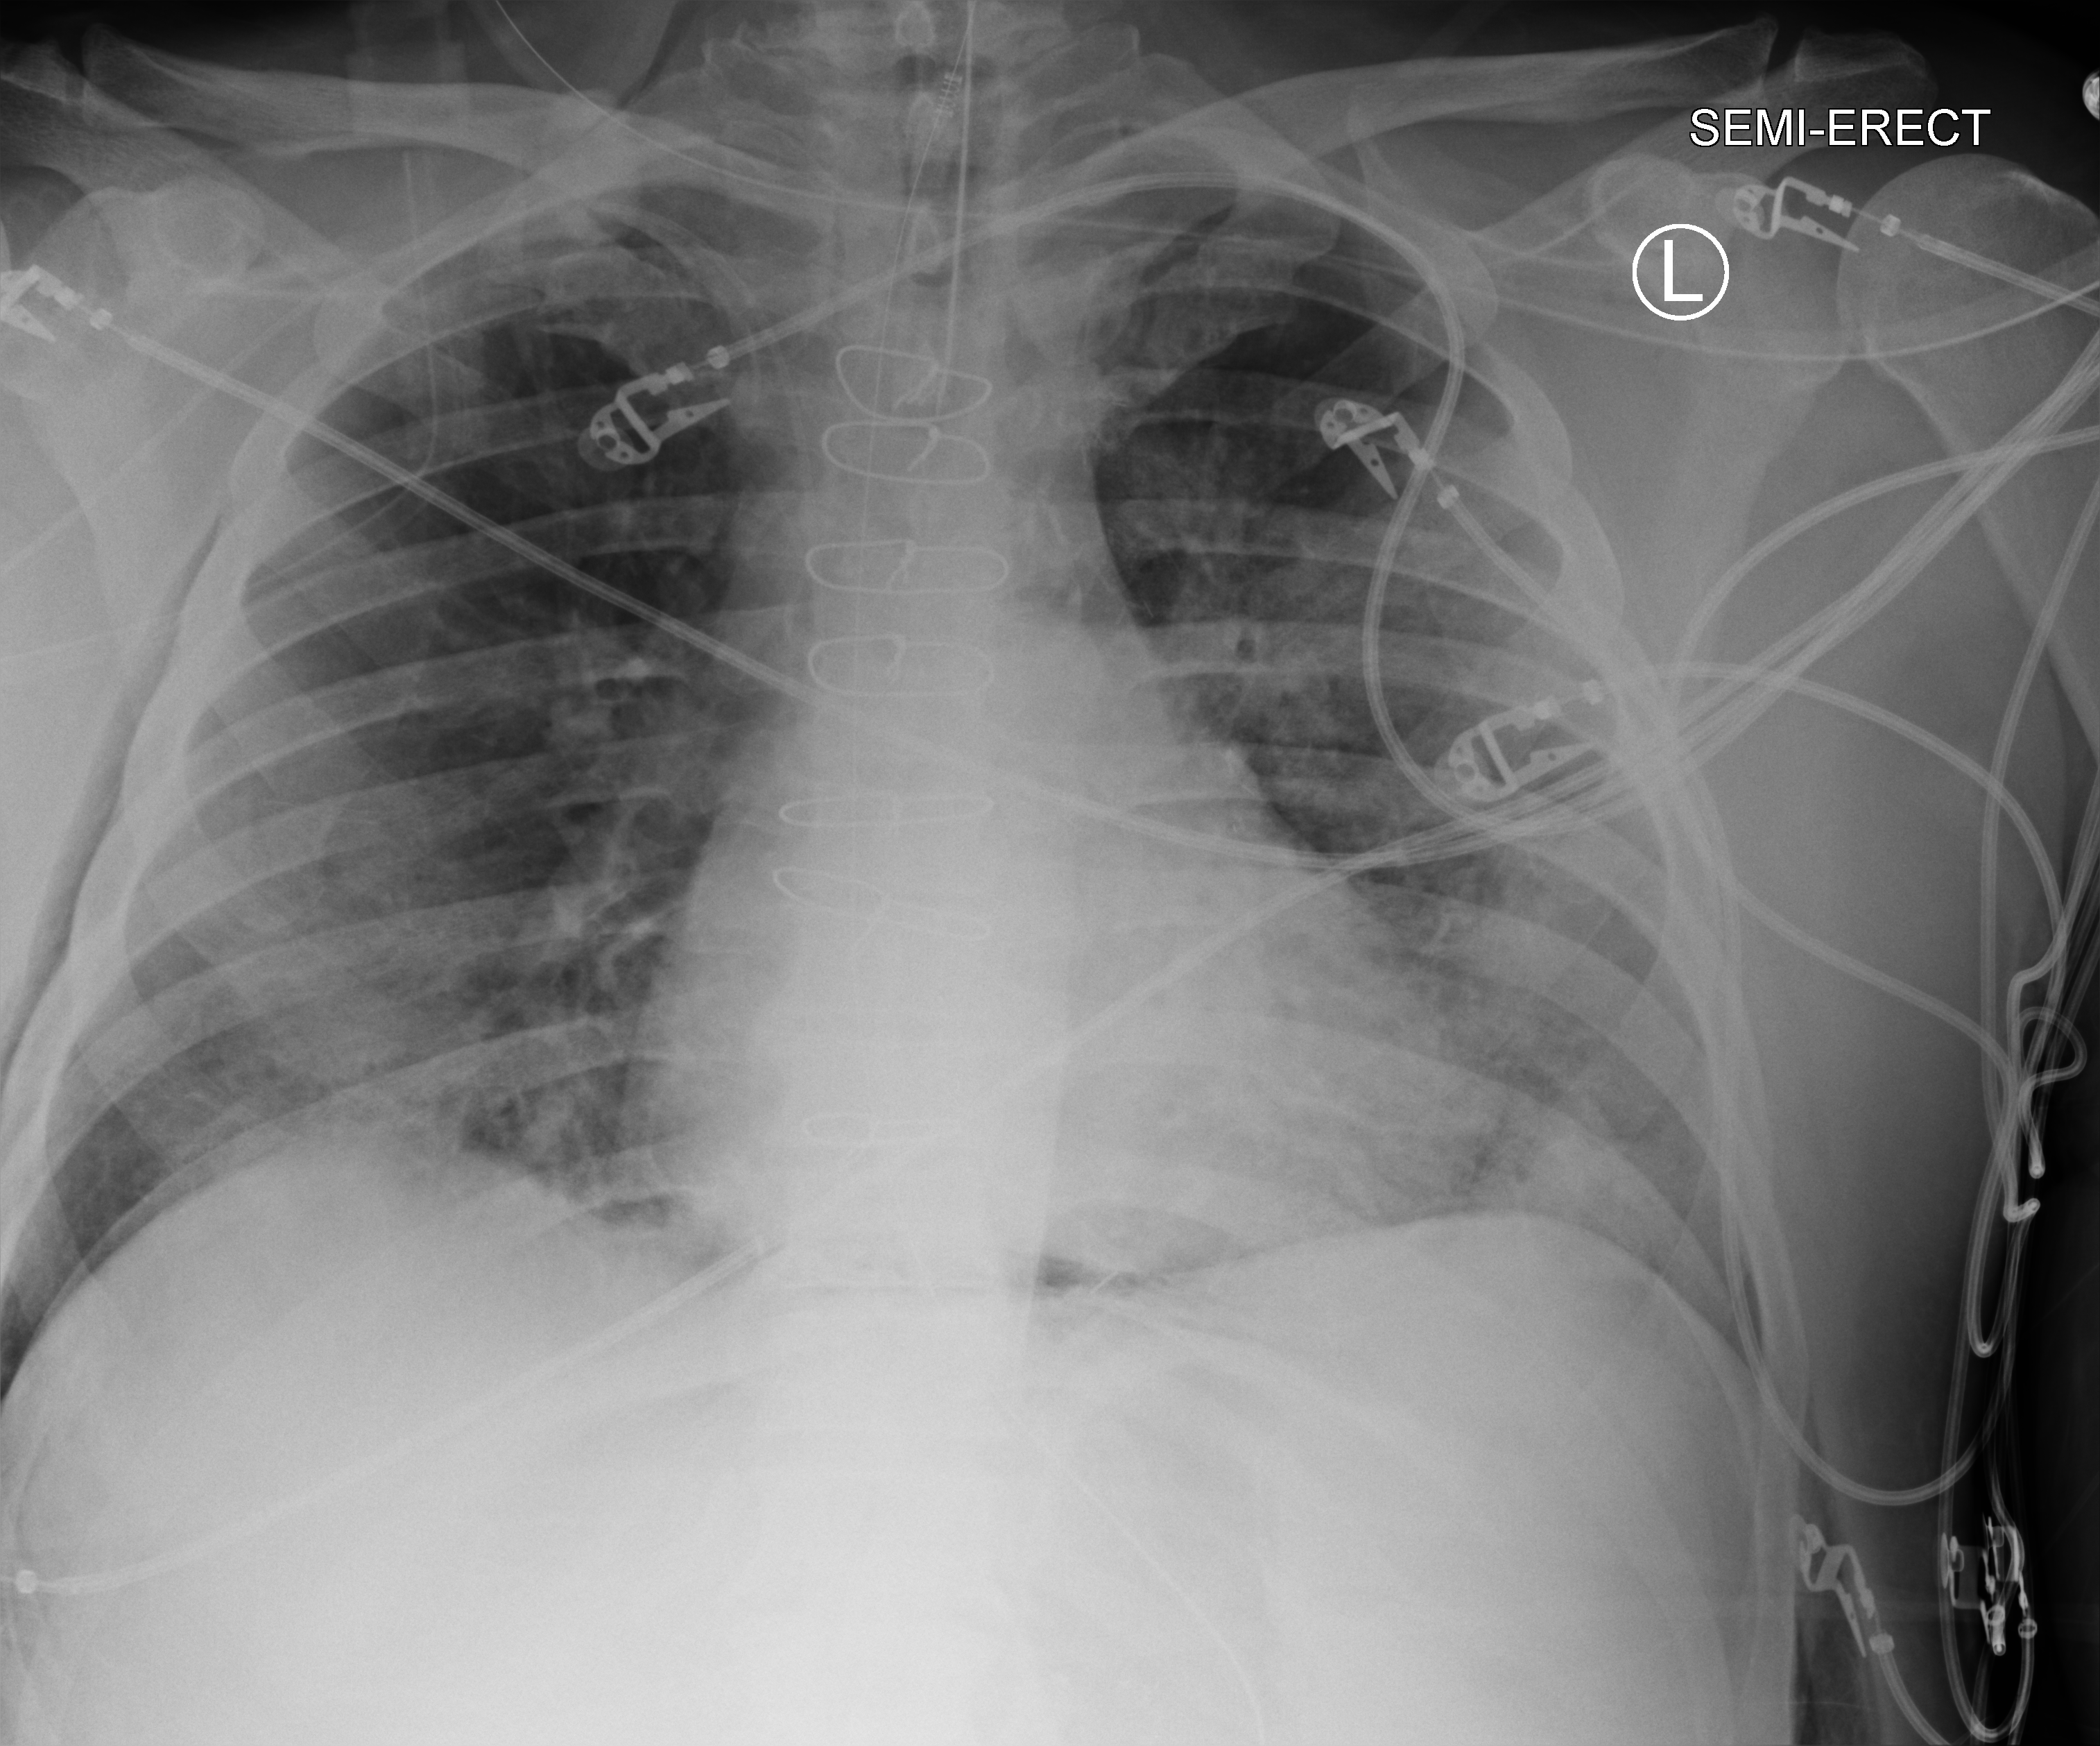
Frontal chest radiograph.
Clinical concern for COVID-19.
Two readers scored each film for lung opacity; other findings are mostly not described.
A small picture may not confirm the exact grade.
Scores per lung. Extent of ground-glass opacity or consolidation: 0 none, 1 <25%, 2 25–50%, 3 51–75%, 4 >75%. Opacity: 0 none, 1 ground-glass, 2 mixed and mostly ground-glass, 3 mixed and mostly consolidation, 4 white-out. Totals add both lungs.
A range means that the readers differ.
Right lung extent 2, opacity 1; left lung extent 3, opacity 1. Mean totals: extent 5 of 8, opacity 2 of 8.